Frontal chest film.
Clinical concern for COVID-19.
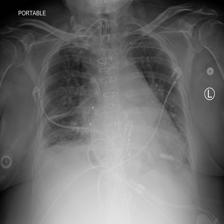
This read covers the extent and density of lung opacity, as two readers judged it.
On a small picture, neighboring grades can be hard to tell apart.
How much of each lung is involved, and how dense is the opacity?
Right lung: one reader saw ground-glass opacity, involving 51–75%; the other saw mixed opacity, mostly ground-glass, involving 51–75%. Left lung: one reader saw ground-glass opacity, involving 25–50%; the other saw mixed opacity, mostly ground-glass, involving 25–50%.